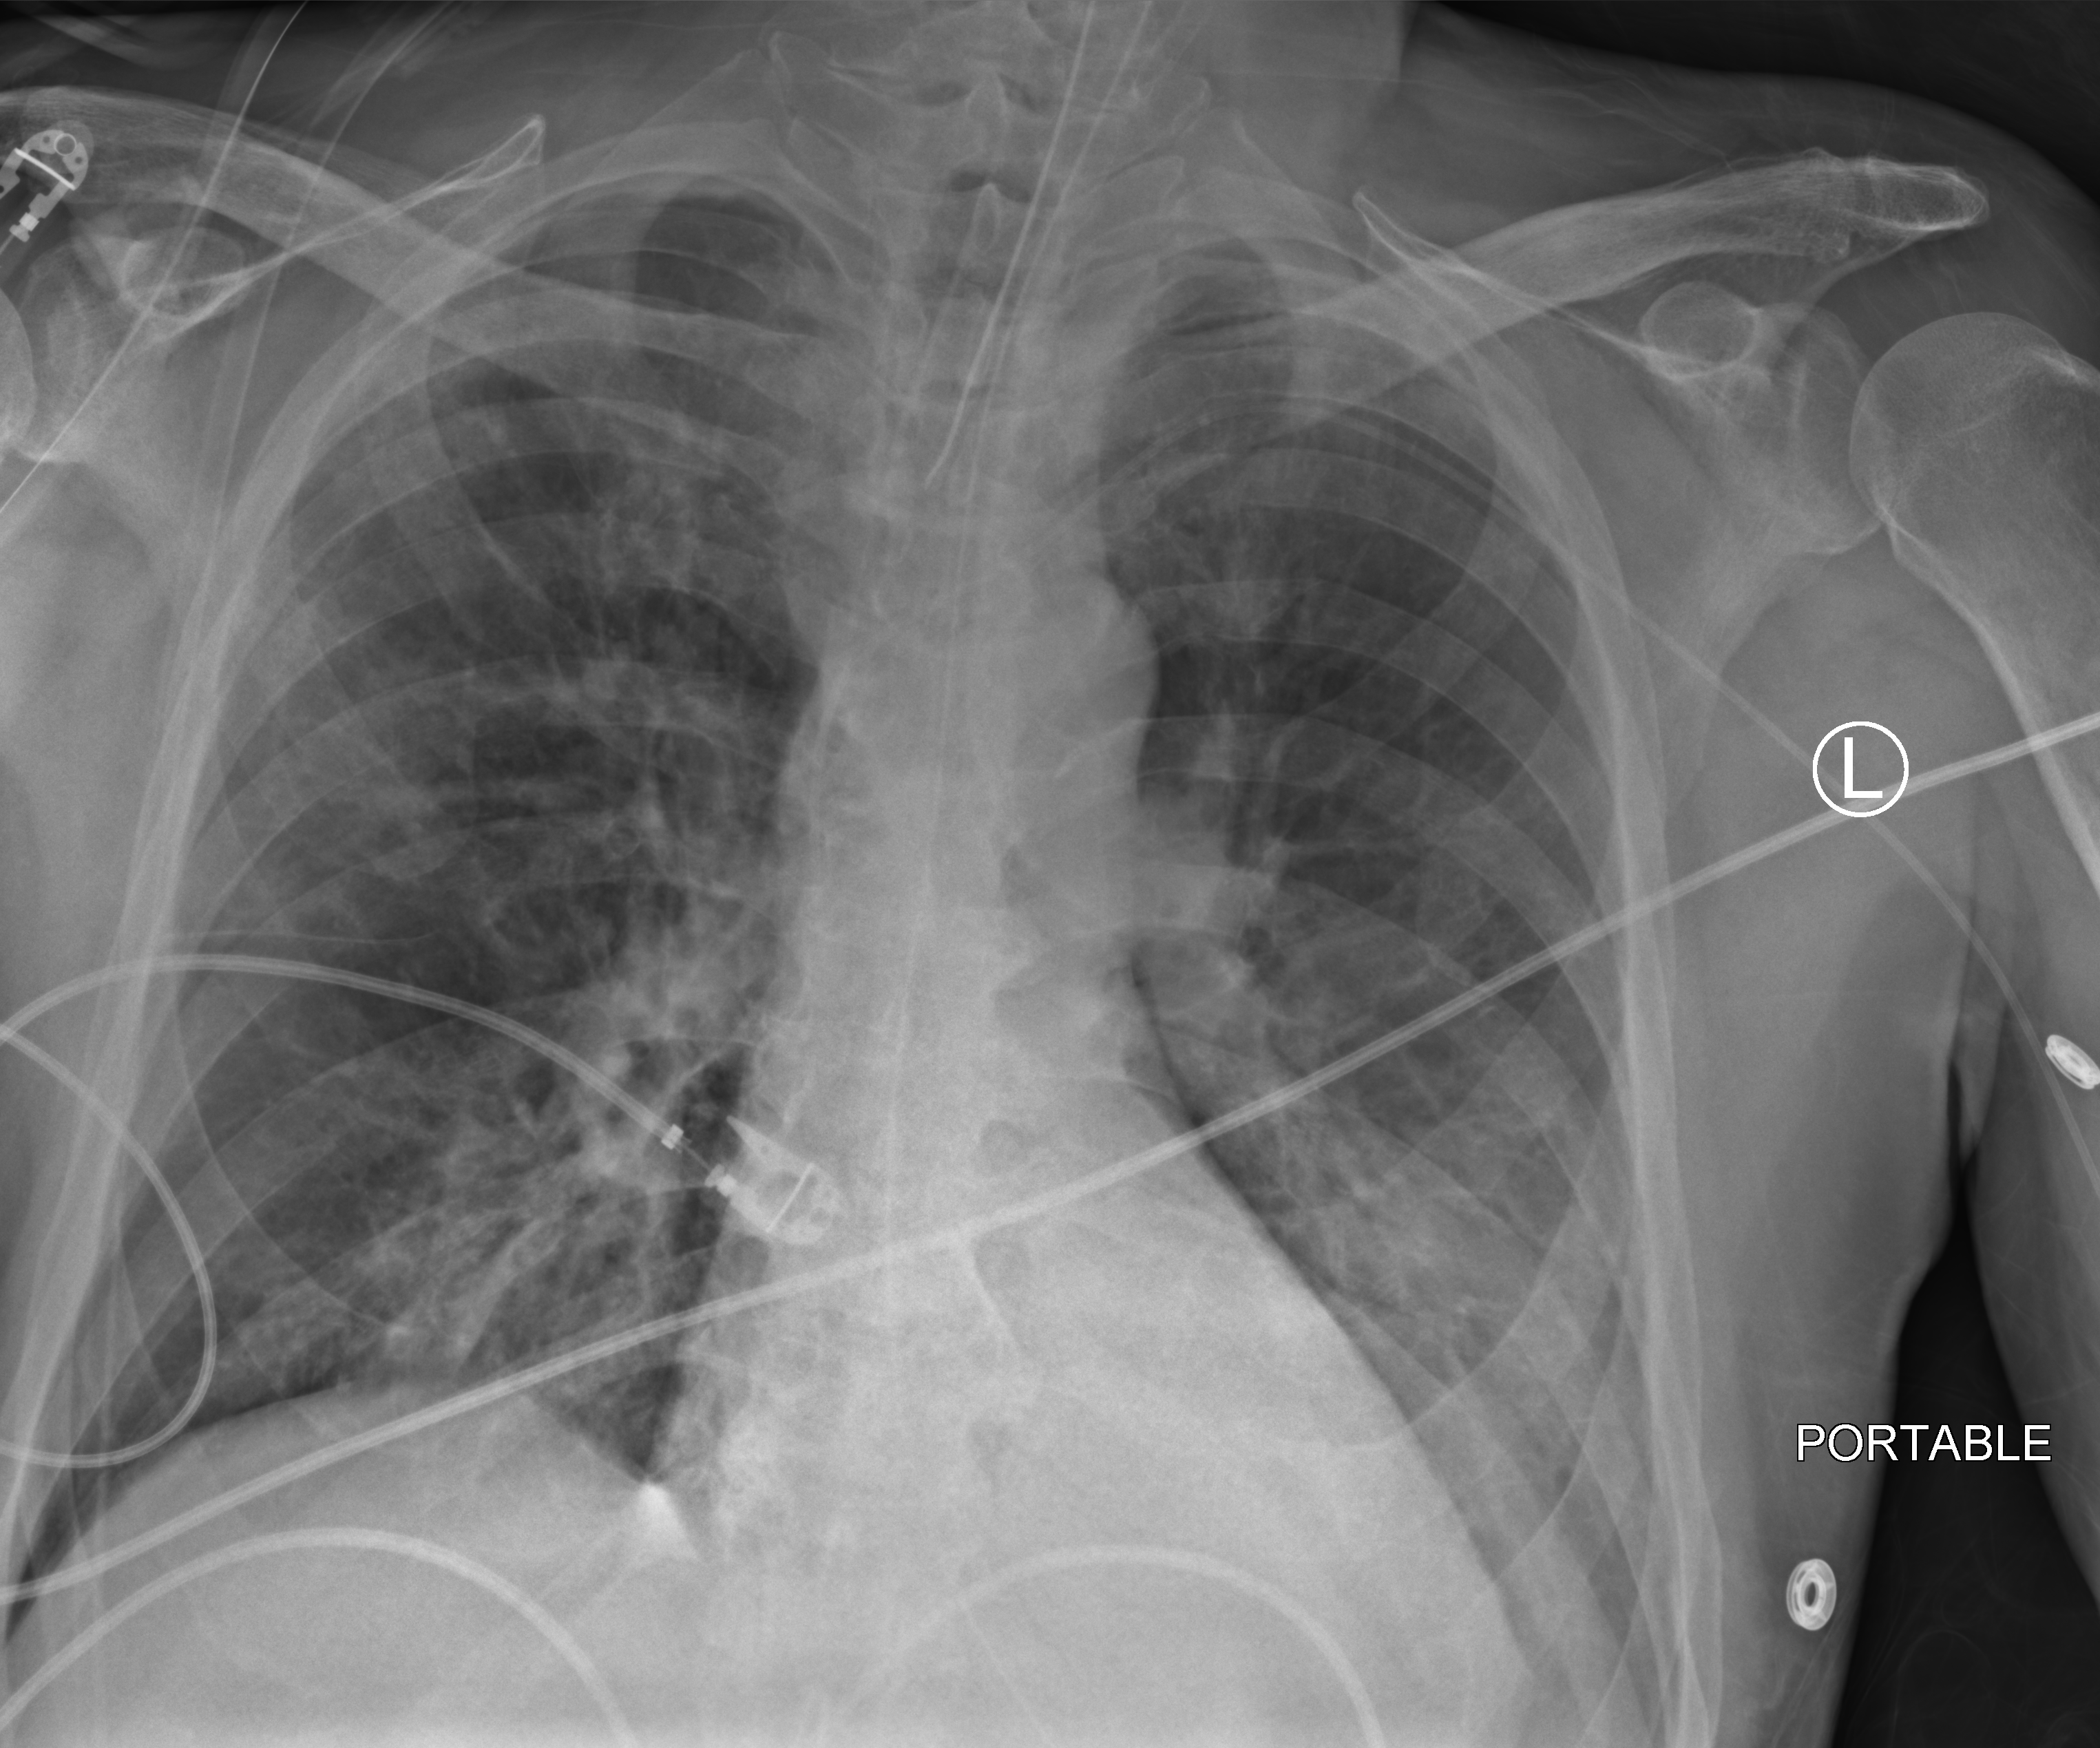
Frontal chest film.
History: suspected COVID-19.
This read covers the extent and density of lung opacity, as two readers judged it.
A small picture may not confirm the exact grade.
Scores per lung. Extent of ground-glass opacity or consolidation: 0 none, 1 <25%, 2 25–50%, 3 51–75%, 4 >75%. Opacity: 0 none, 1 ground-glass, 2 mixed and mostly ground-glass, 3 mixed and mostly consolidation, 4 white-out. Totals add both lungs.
Reader 1: extent right 4, left 3 (total 7); opacity right 2, left 2 (total 4).
Reader 2: extent right 4, left 4 (total 8); opacity right 2, left 2 (total 4).